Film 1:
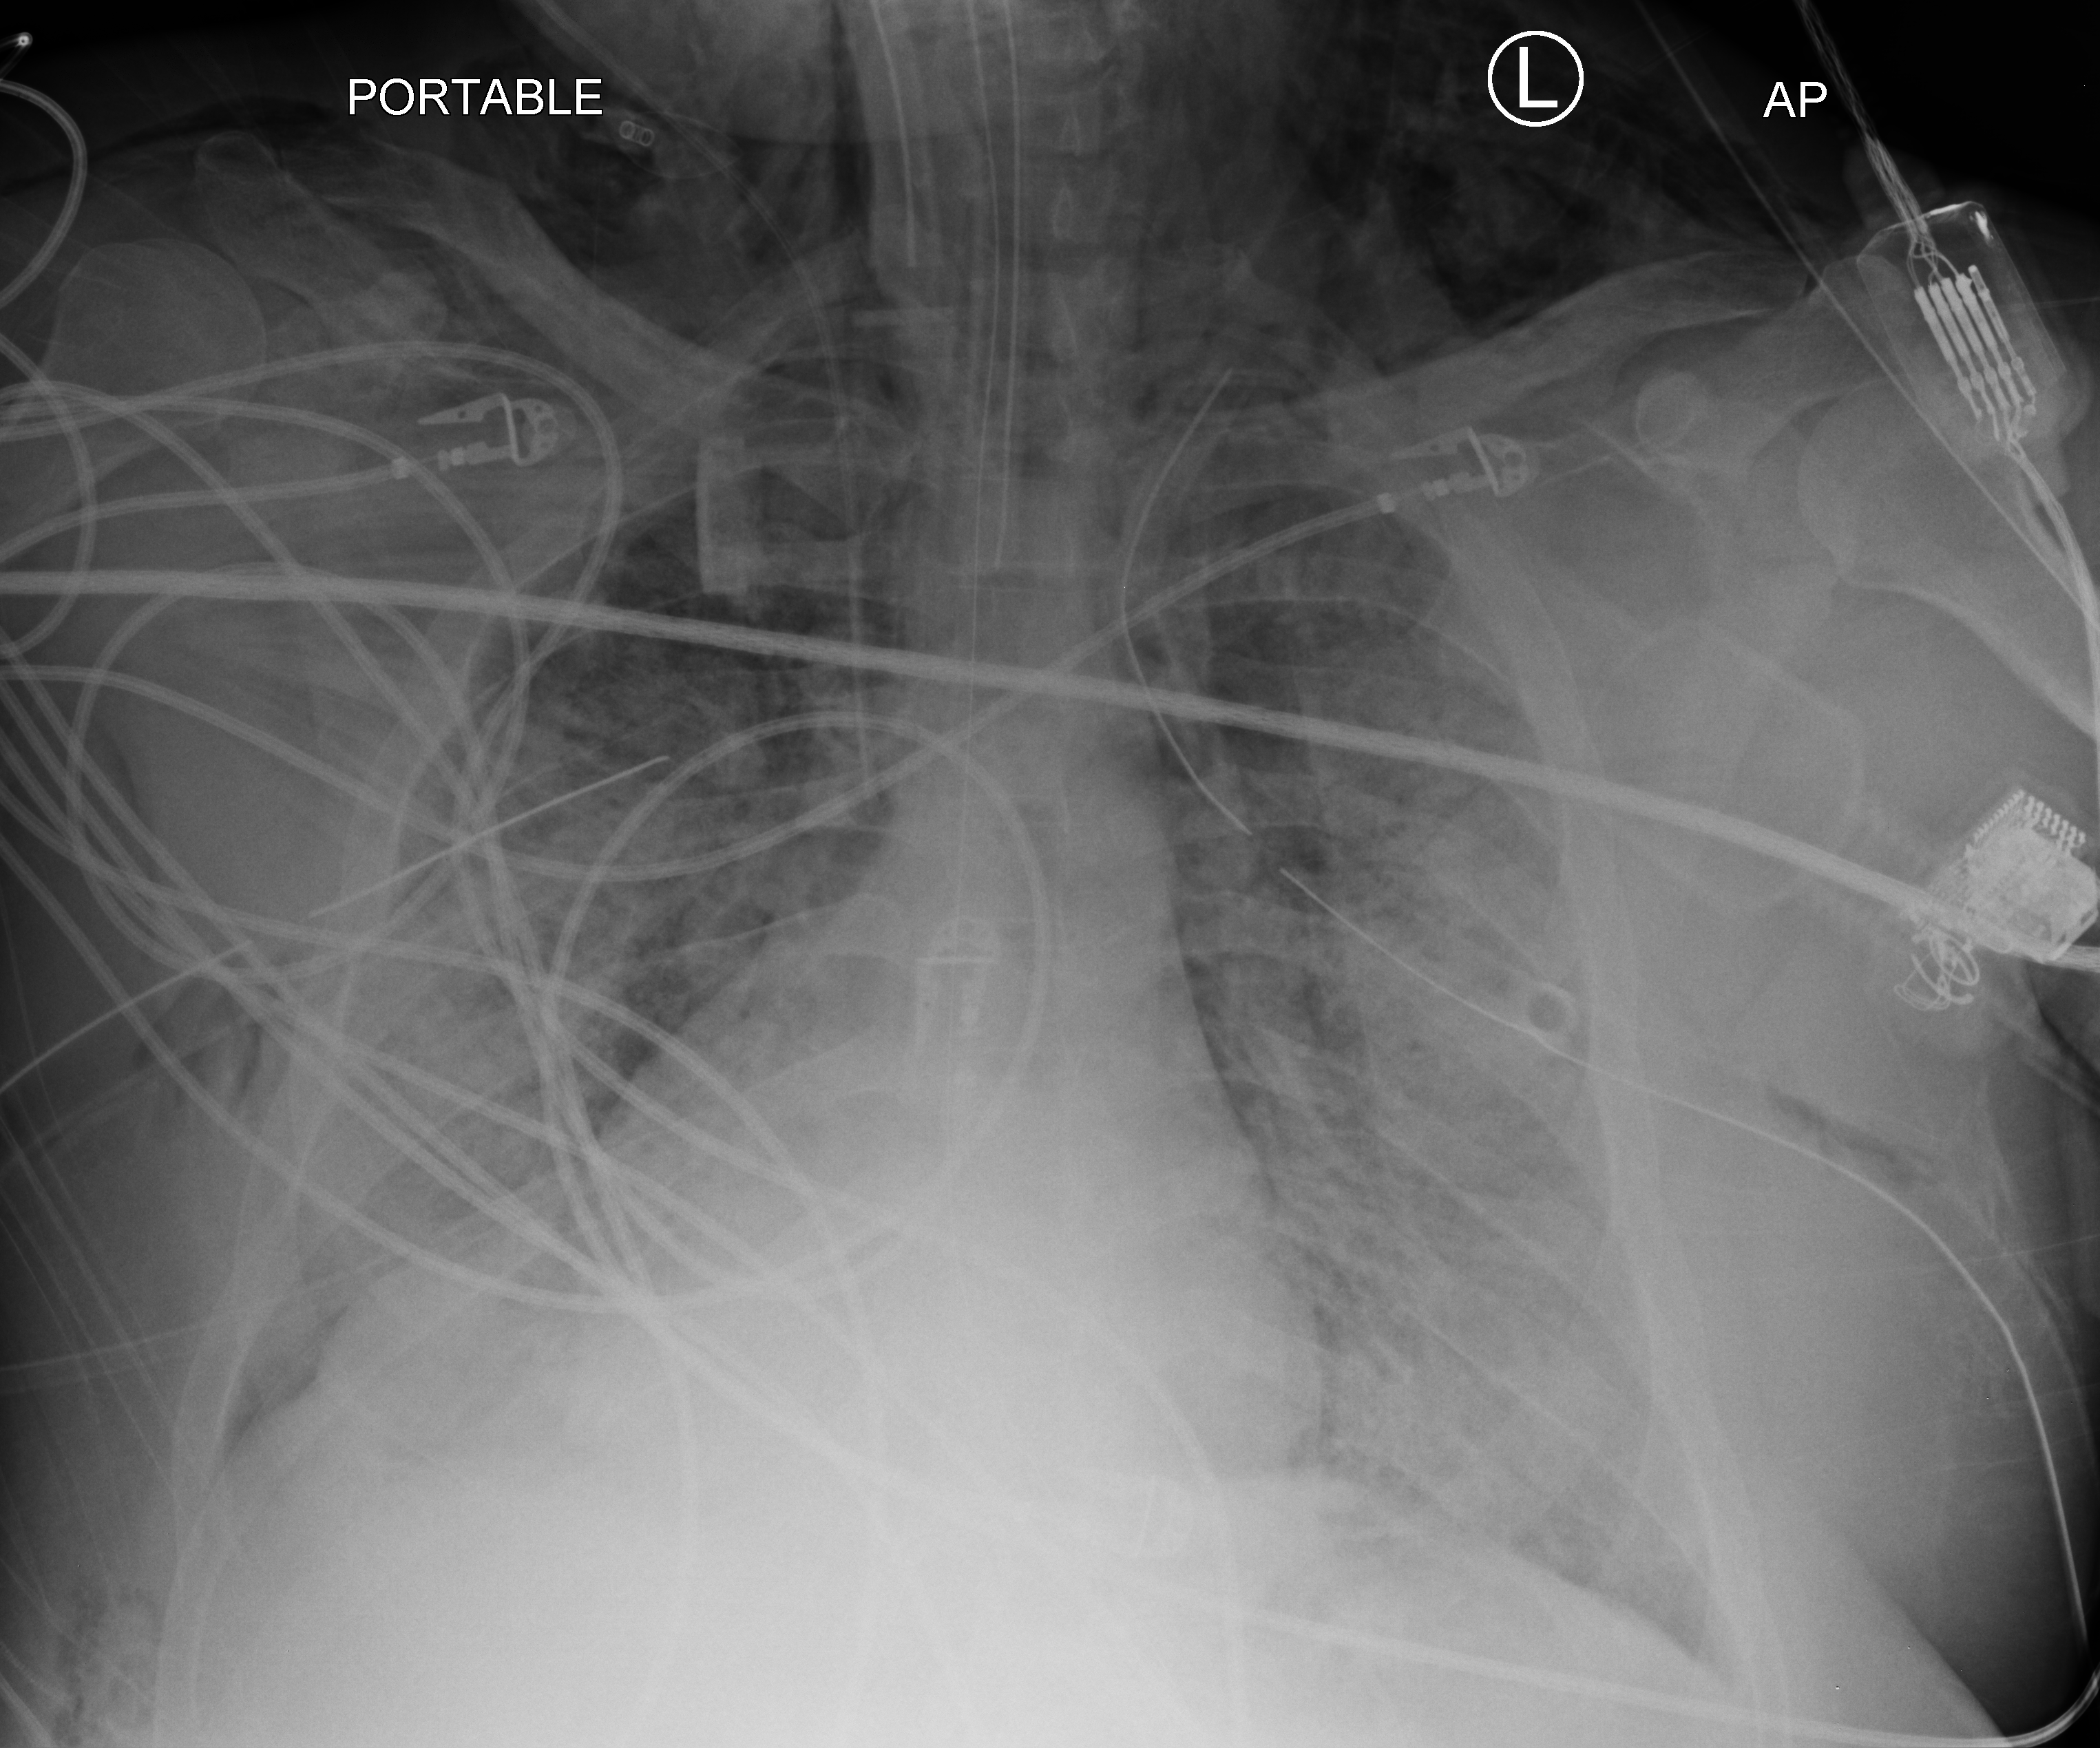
Frontal chest film.
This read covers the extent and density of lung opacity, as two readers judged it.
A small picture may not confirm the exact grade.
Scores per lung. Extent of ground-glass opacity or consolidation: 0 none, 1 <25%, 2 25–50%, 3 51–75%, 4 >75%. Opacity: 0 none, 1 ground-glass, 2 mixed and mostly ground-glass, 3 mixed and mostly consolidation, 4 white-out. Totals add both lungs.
{"reads": [{"right_extent": 4, "right_opacity": 3, "left_extent": 4, "left_opacity": 3}, {"right_extent": 4, "right_opacity": 3, "left_extent": 4, "left_opacity": 3}]}
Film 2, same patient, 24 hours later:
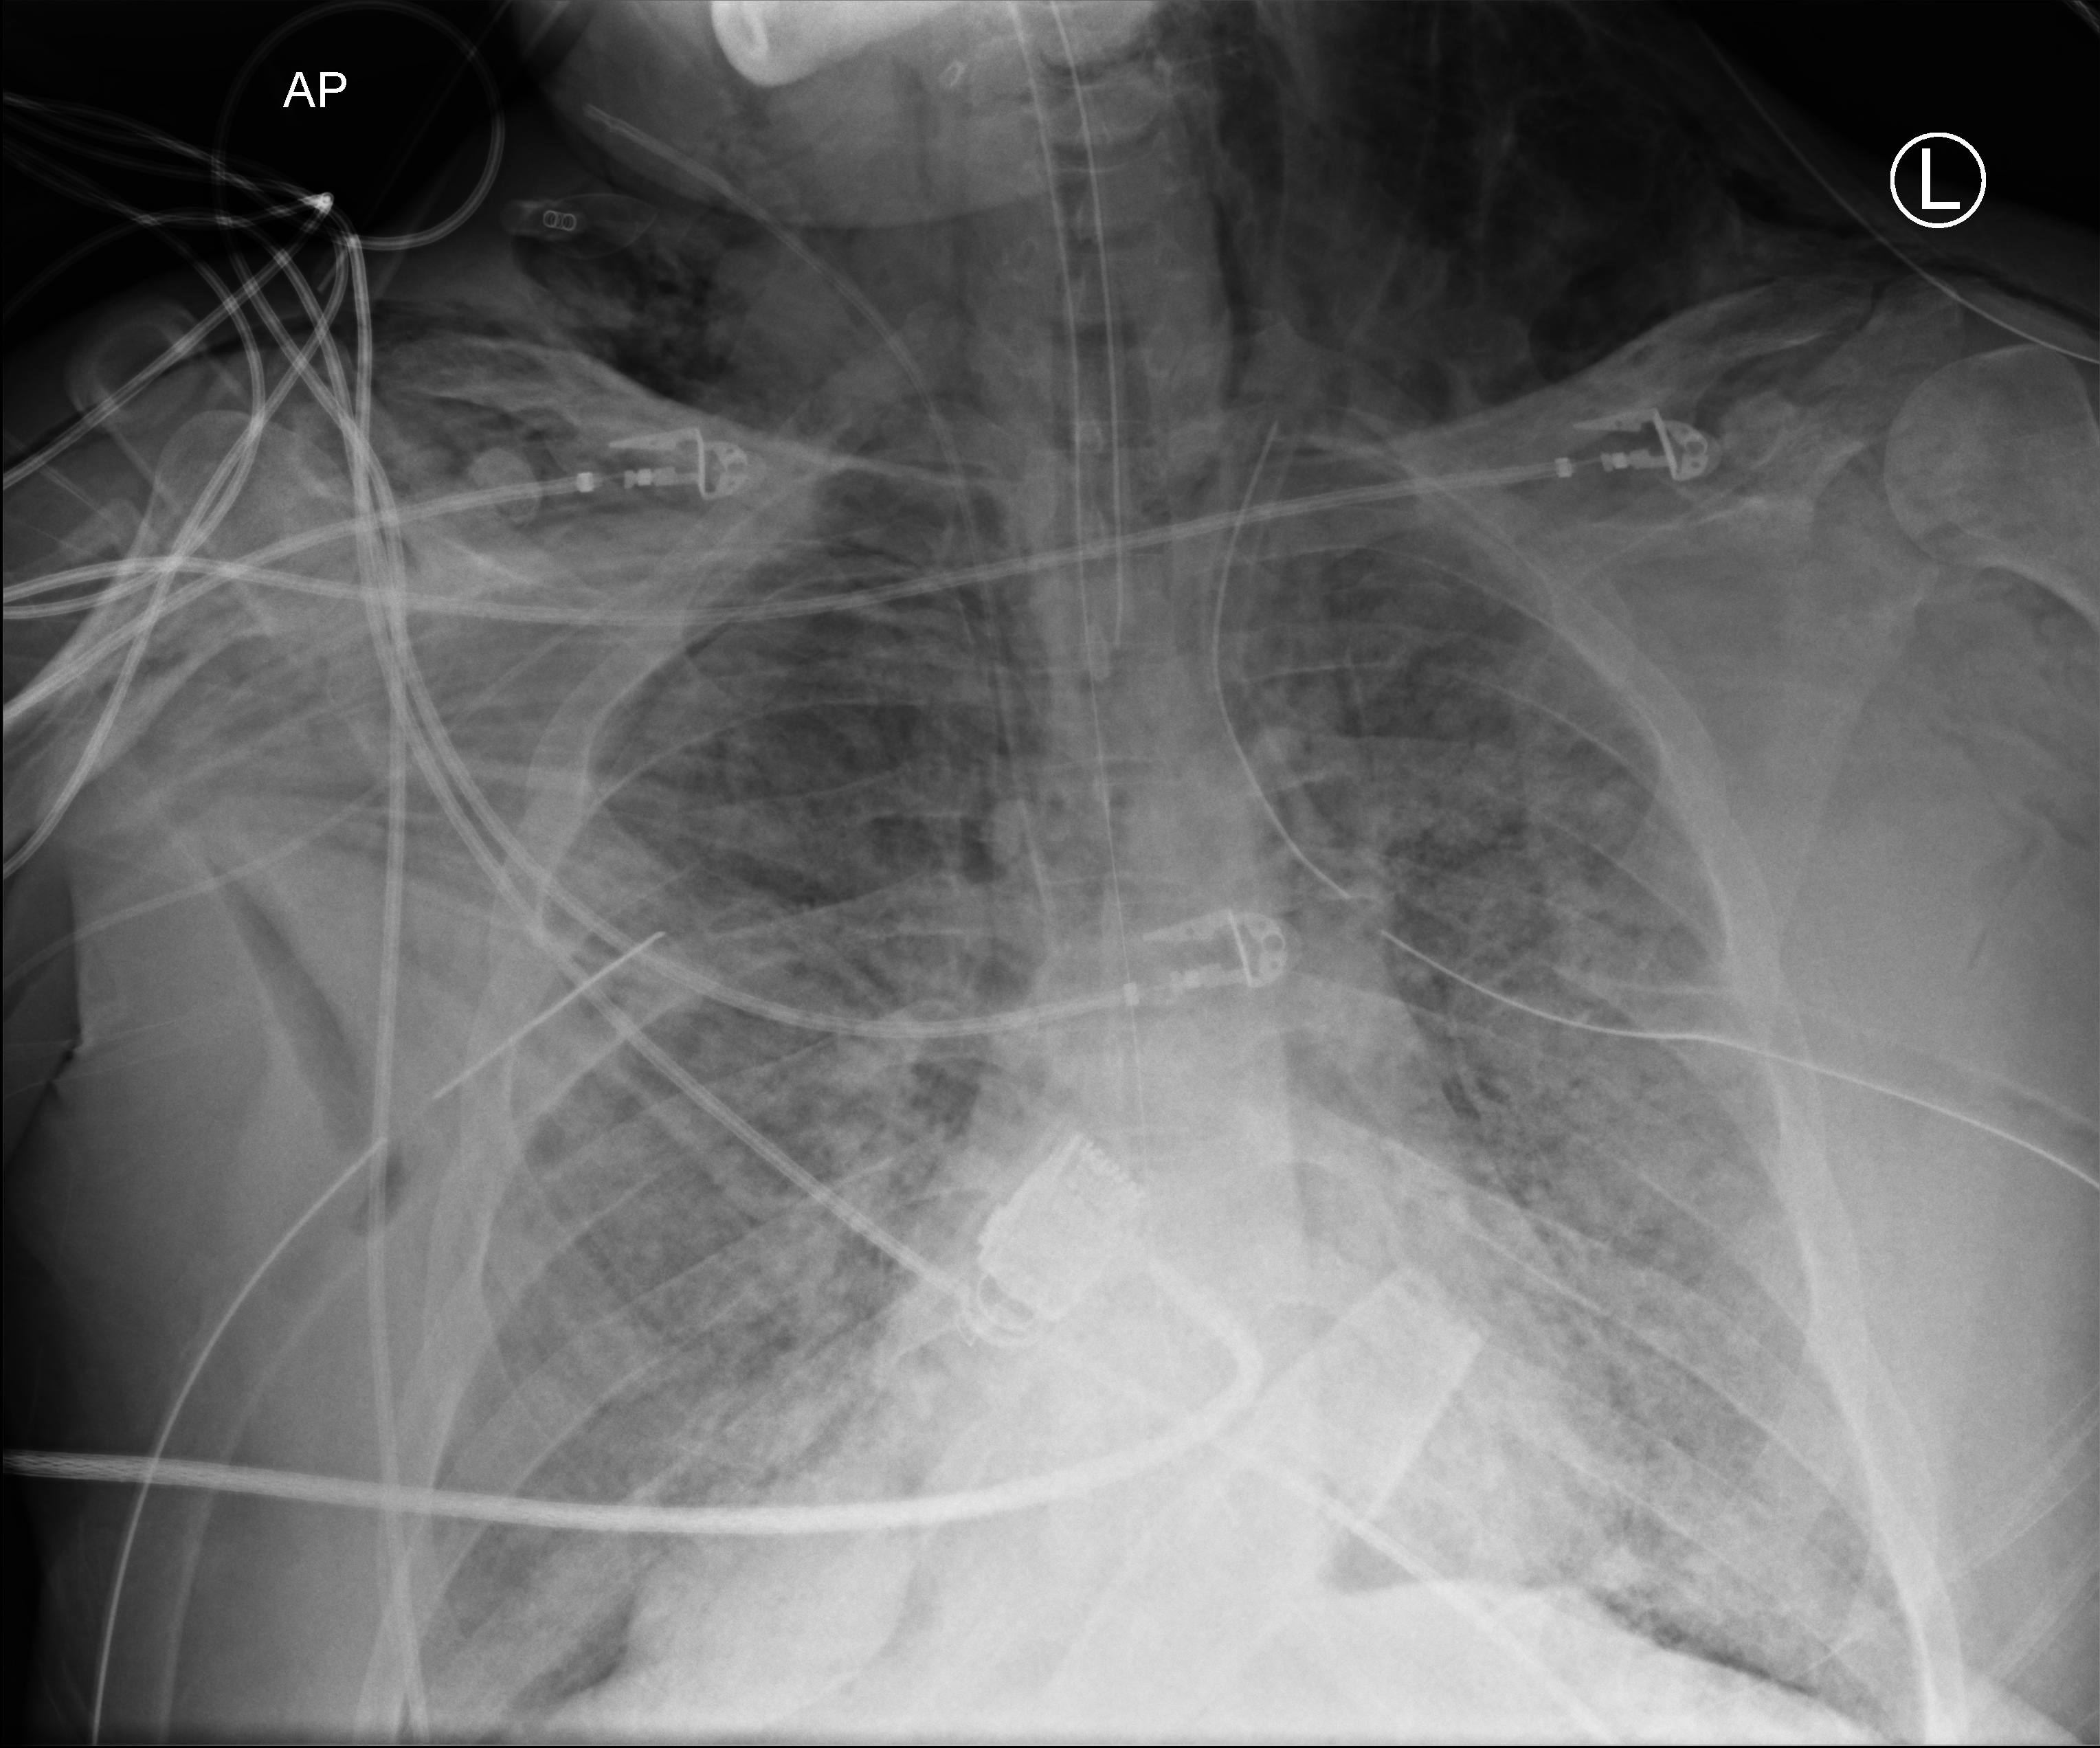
{"reads": [{"right_extent": 4, "right_opacity": 3, "left_extent": 4, "left_opacity": 3}, {"right_extent": 4, "right_opacity": 2, "left_extent": 4, "left_opacity": 2}]}
The first and last films have the same mean total extent, 8 of 8.